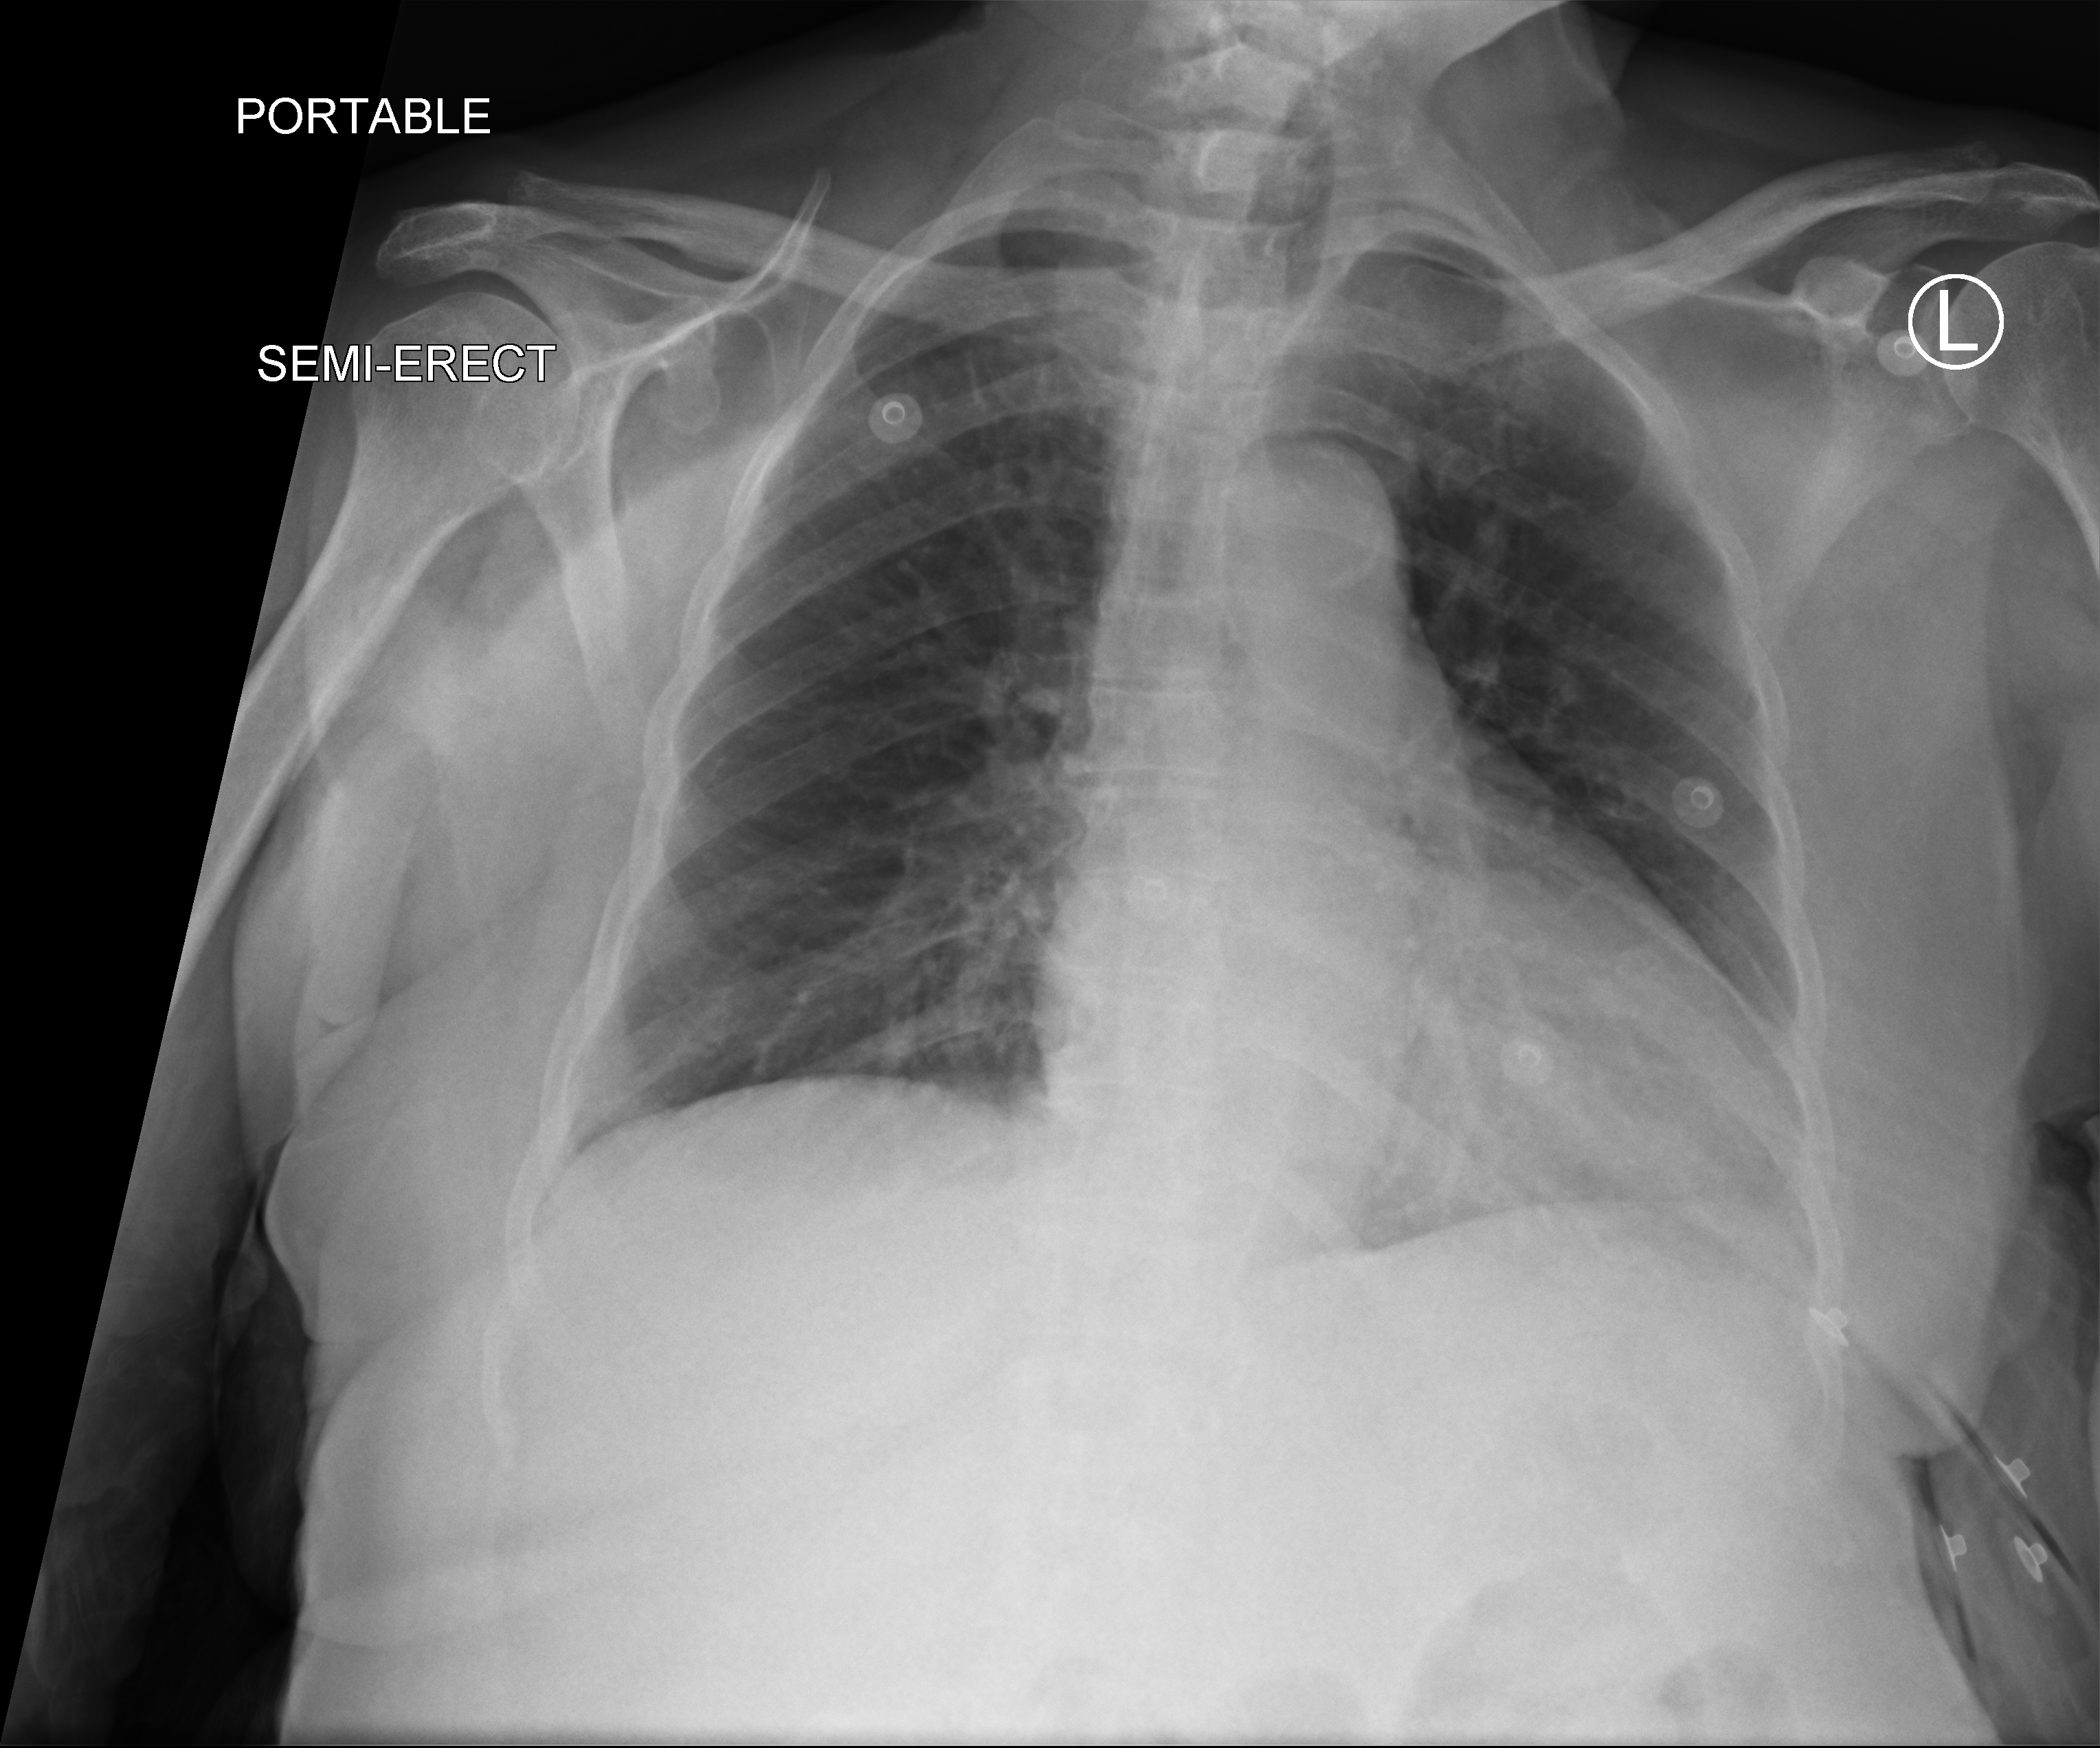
Chest X-ray, frontal view.
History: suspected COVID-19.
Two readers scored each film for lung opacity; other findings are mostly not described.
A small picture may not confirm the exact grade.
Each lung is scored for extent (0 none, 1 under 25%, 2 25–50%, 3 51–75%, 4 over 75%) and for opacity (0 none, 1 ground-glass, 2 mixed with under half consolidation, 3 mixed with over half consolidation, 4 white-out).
Reader 1: extent right 1, left 2 (total 3); opacity right 1, left 1 (total 2).
Reader 2: extent right 1, left 1 (total 2); opacity right 1, left 1 (total 2).